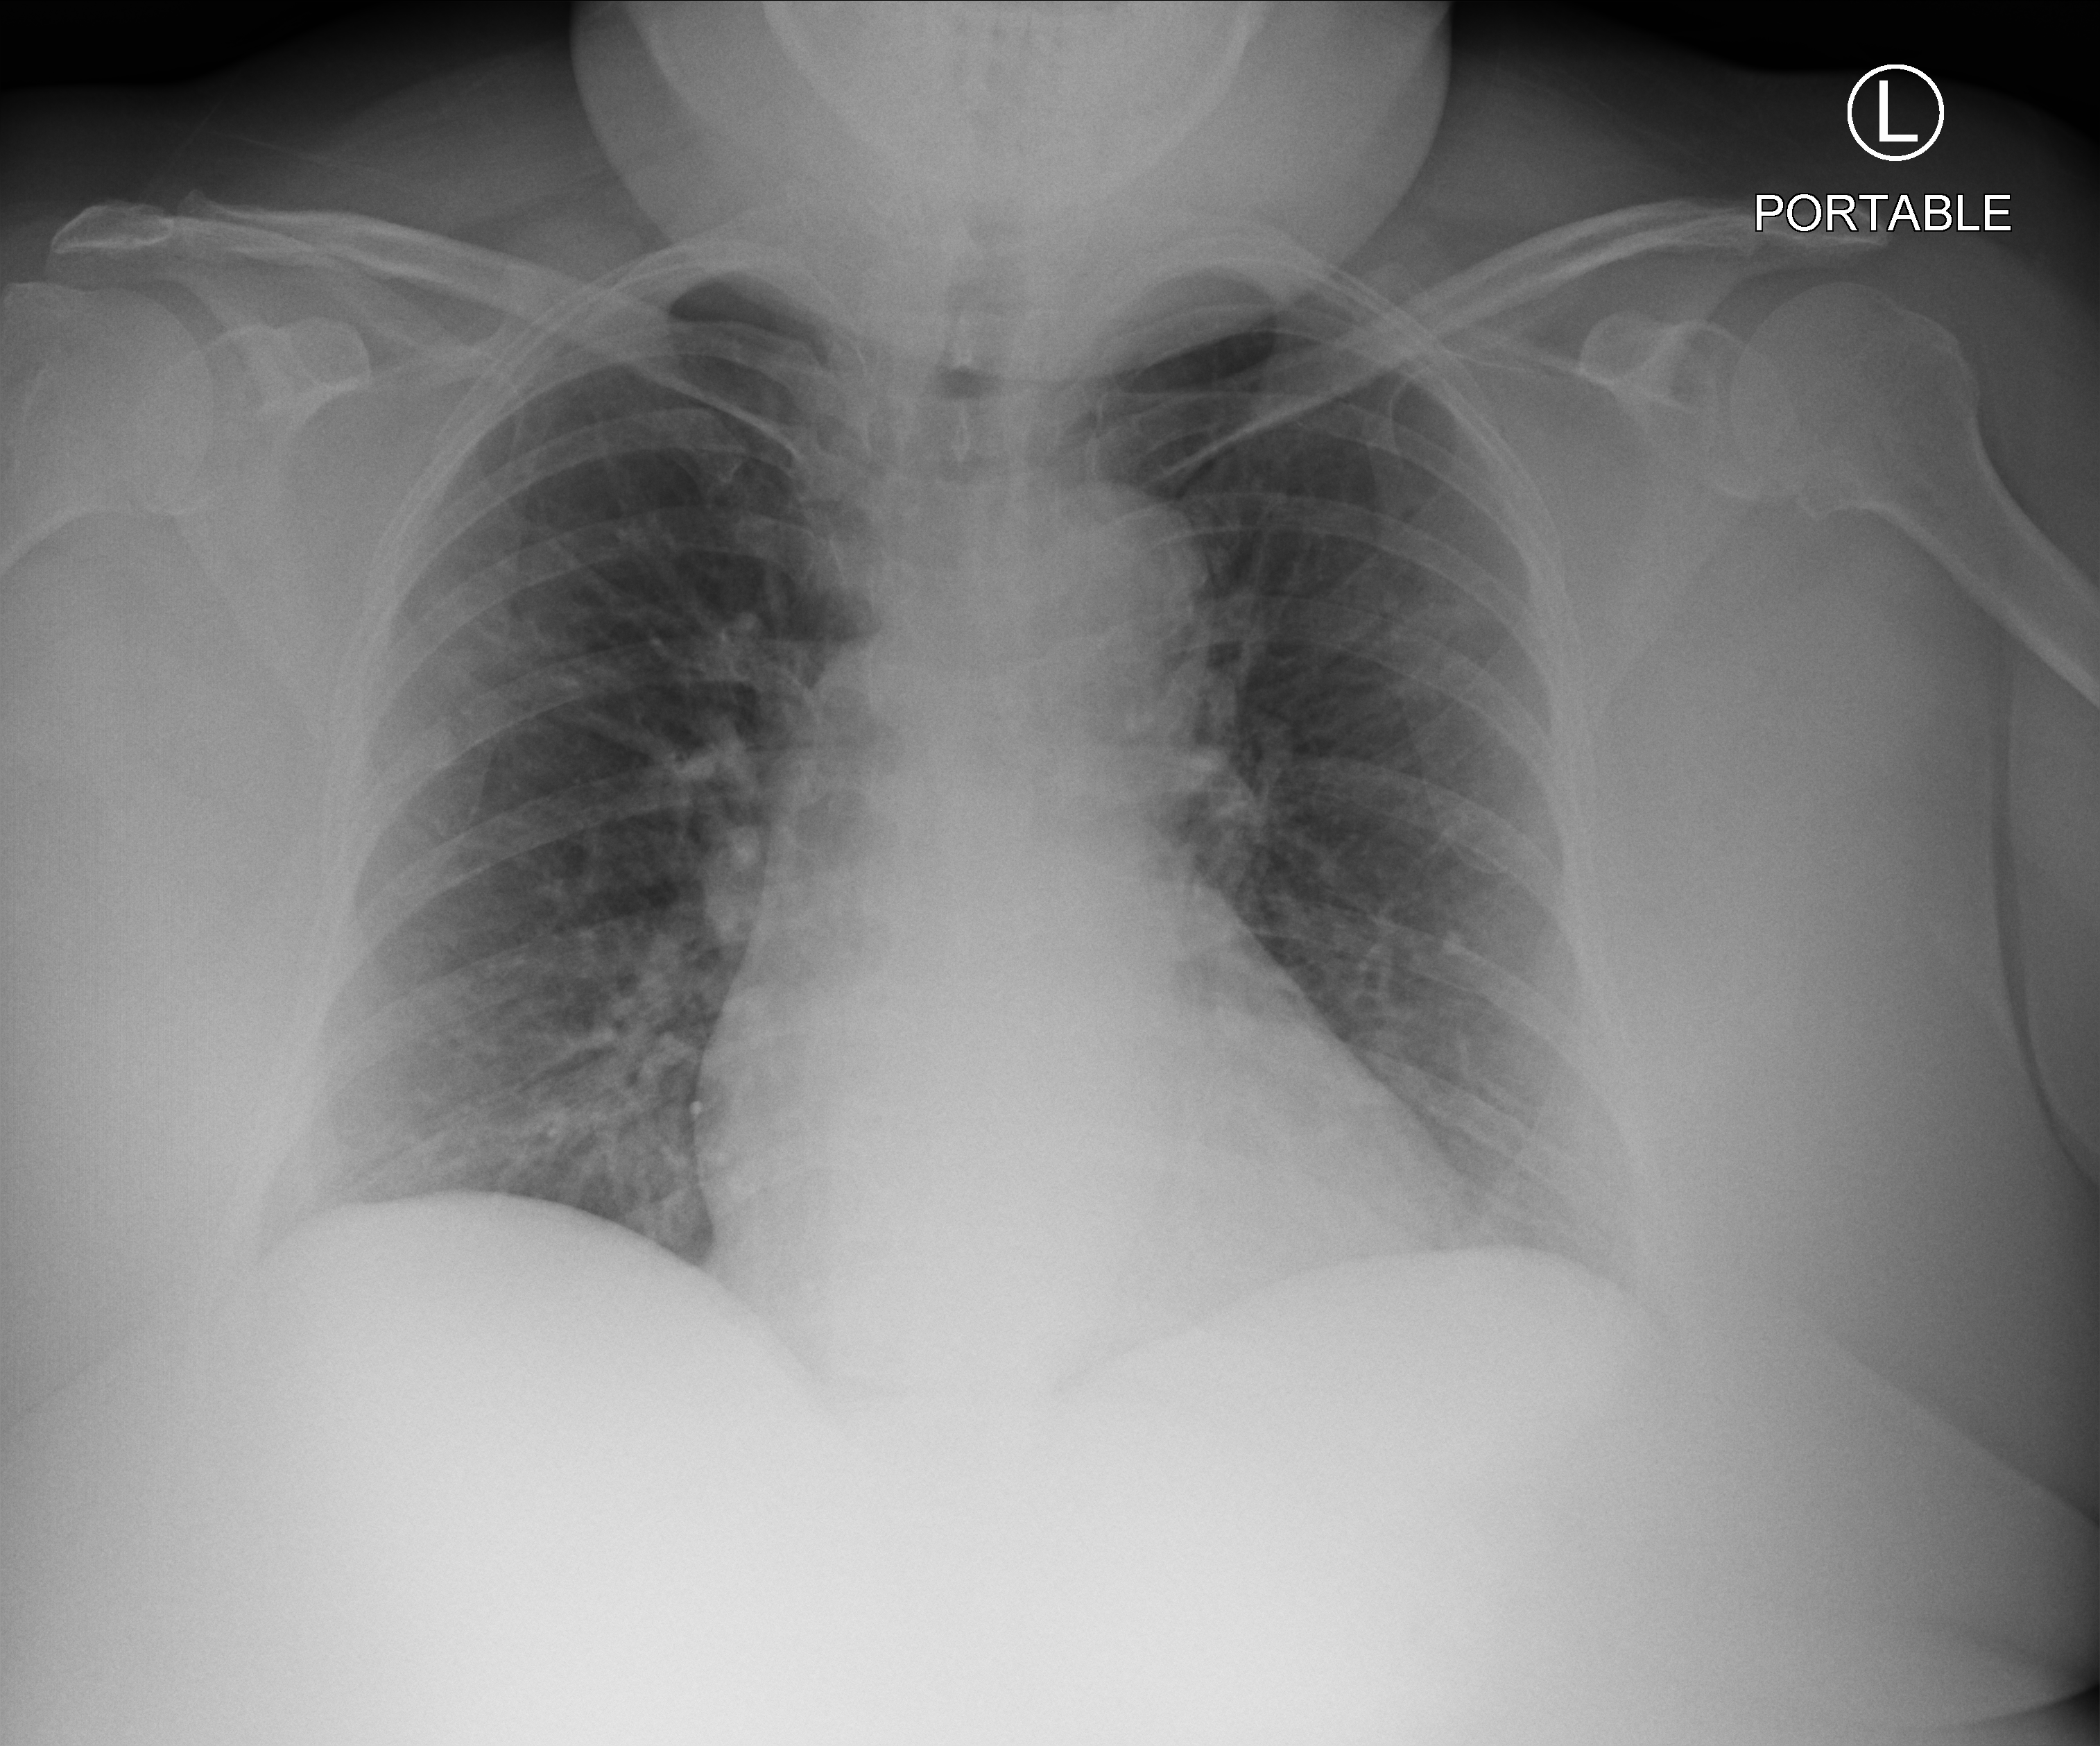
Chest X-ray, frontal view.
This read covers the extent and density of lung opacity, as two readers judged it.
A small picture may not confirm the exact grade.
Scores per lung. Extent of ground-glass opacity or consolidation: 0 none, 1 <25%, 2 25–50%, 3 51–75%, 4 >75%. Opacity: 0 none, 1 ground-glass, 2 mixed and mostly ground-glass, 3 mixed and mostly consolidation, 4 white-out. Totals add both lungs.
Reader 1: extent right 0, left 0 (total 0); opacity right 0, left 0 (total 0).
Reader 2: extent right 1, left 1 (total 2); opacity right 1, left 1 (total 2).